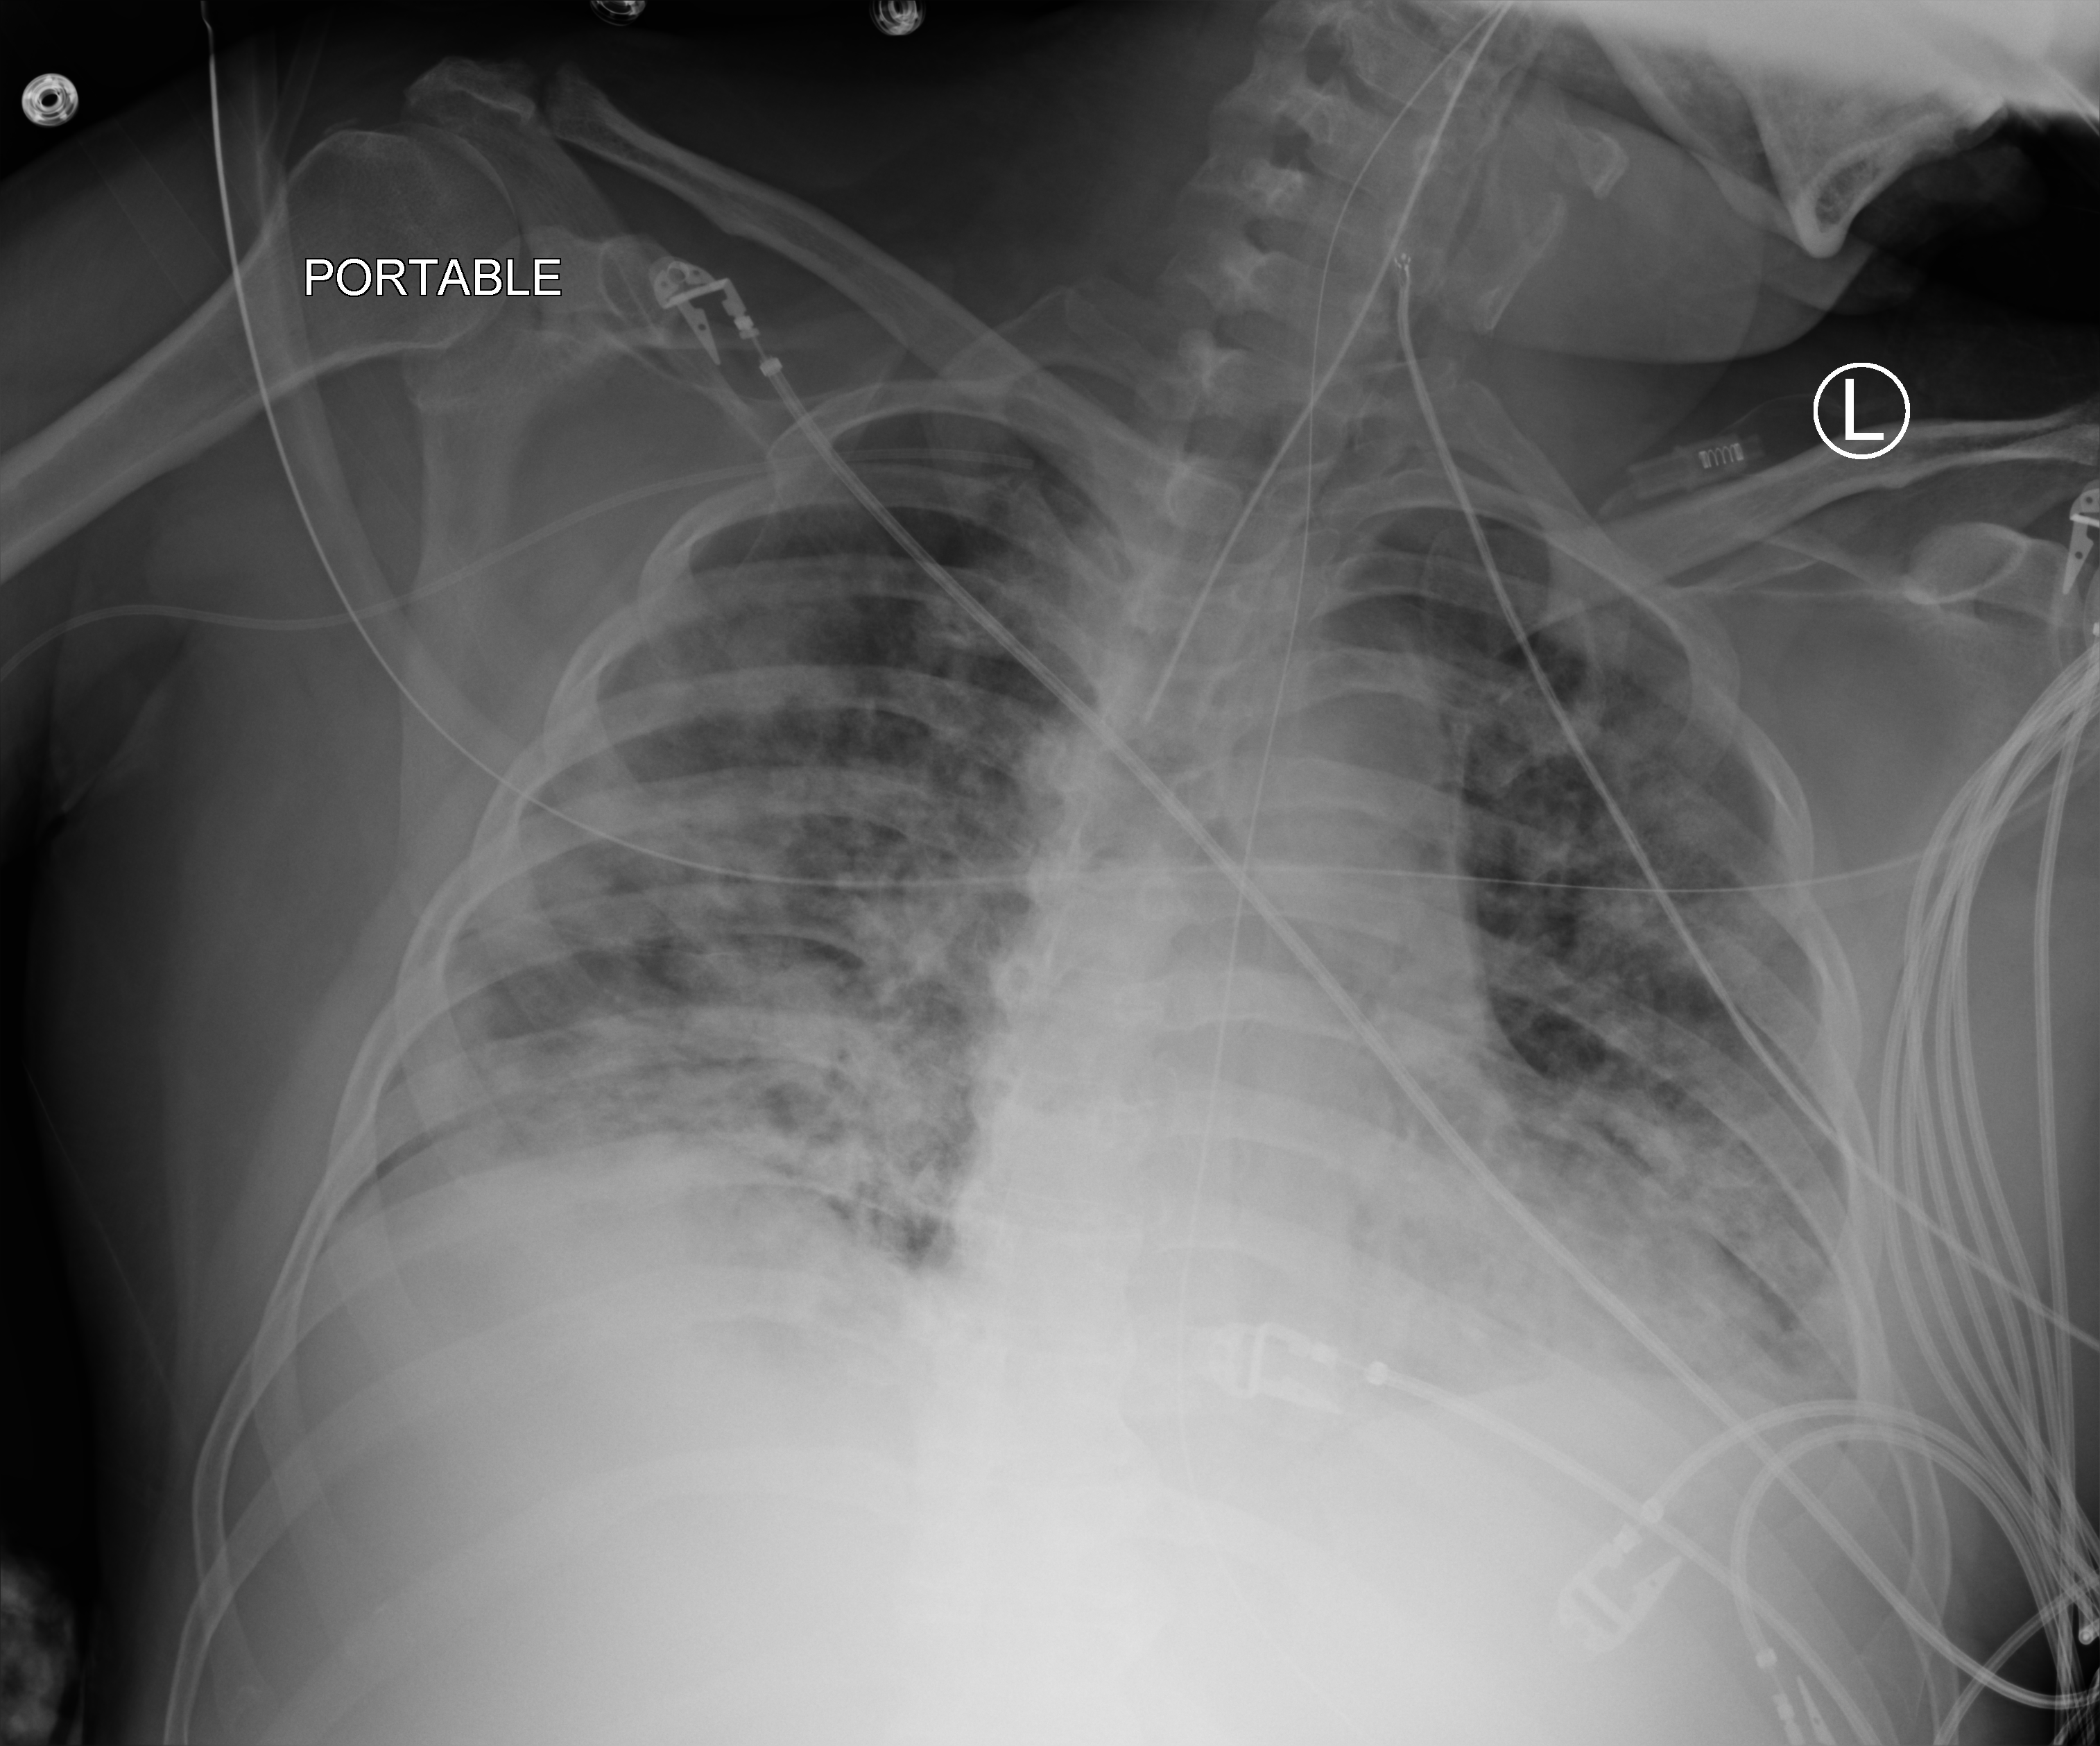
Chest X-ray, frontal view.
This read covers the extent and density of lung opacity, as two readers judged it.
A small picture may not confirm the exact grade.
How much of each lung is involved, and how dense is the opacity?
Right lung: mixed opacity, mostly consolidation, involving 51–100% (readers differ). Left lung: mixed opacity, mostly consolidation, involving over 75%.